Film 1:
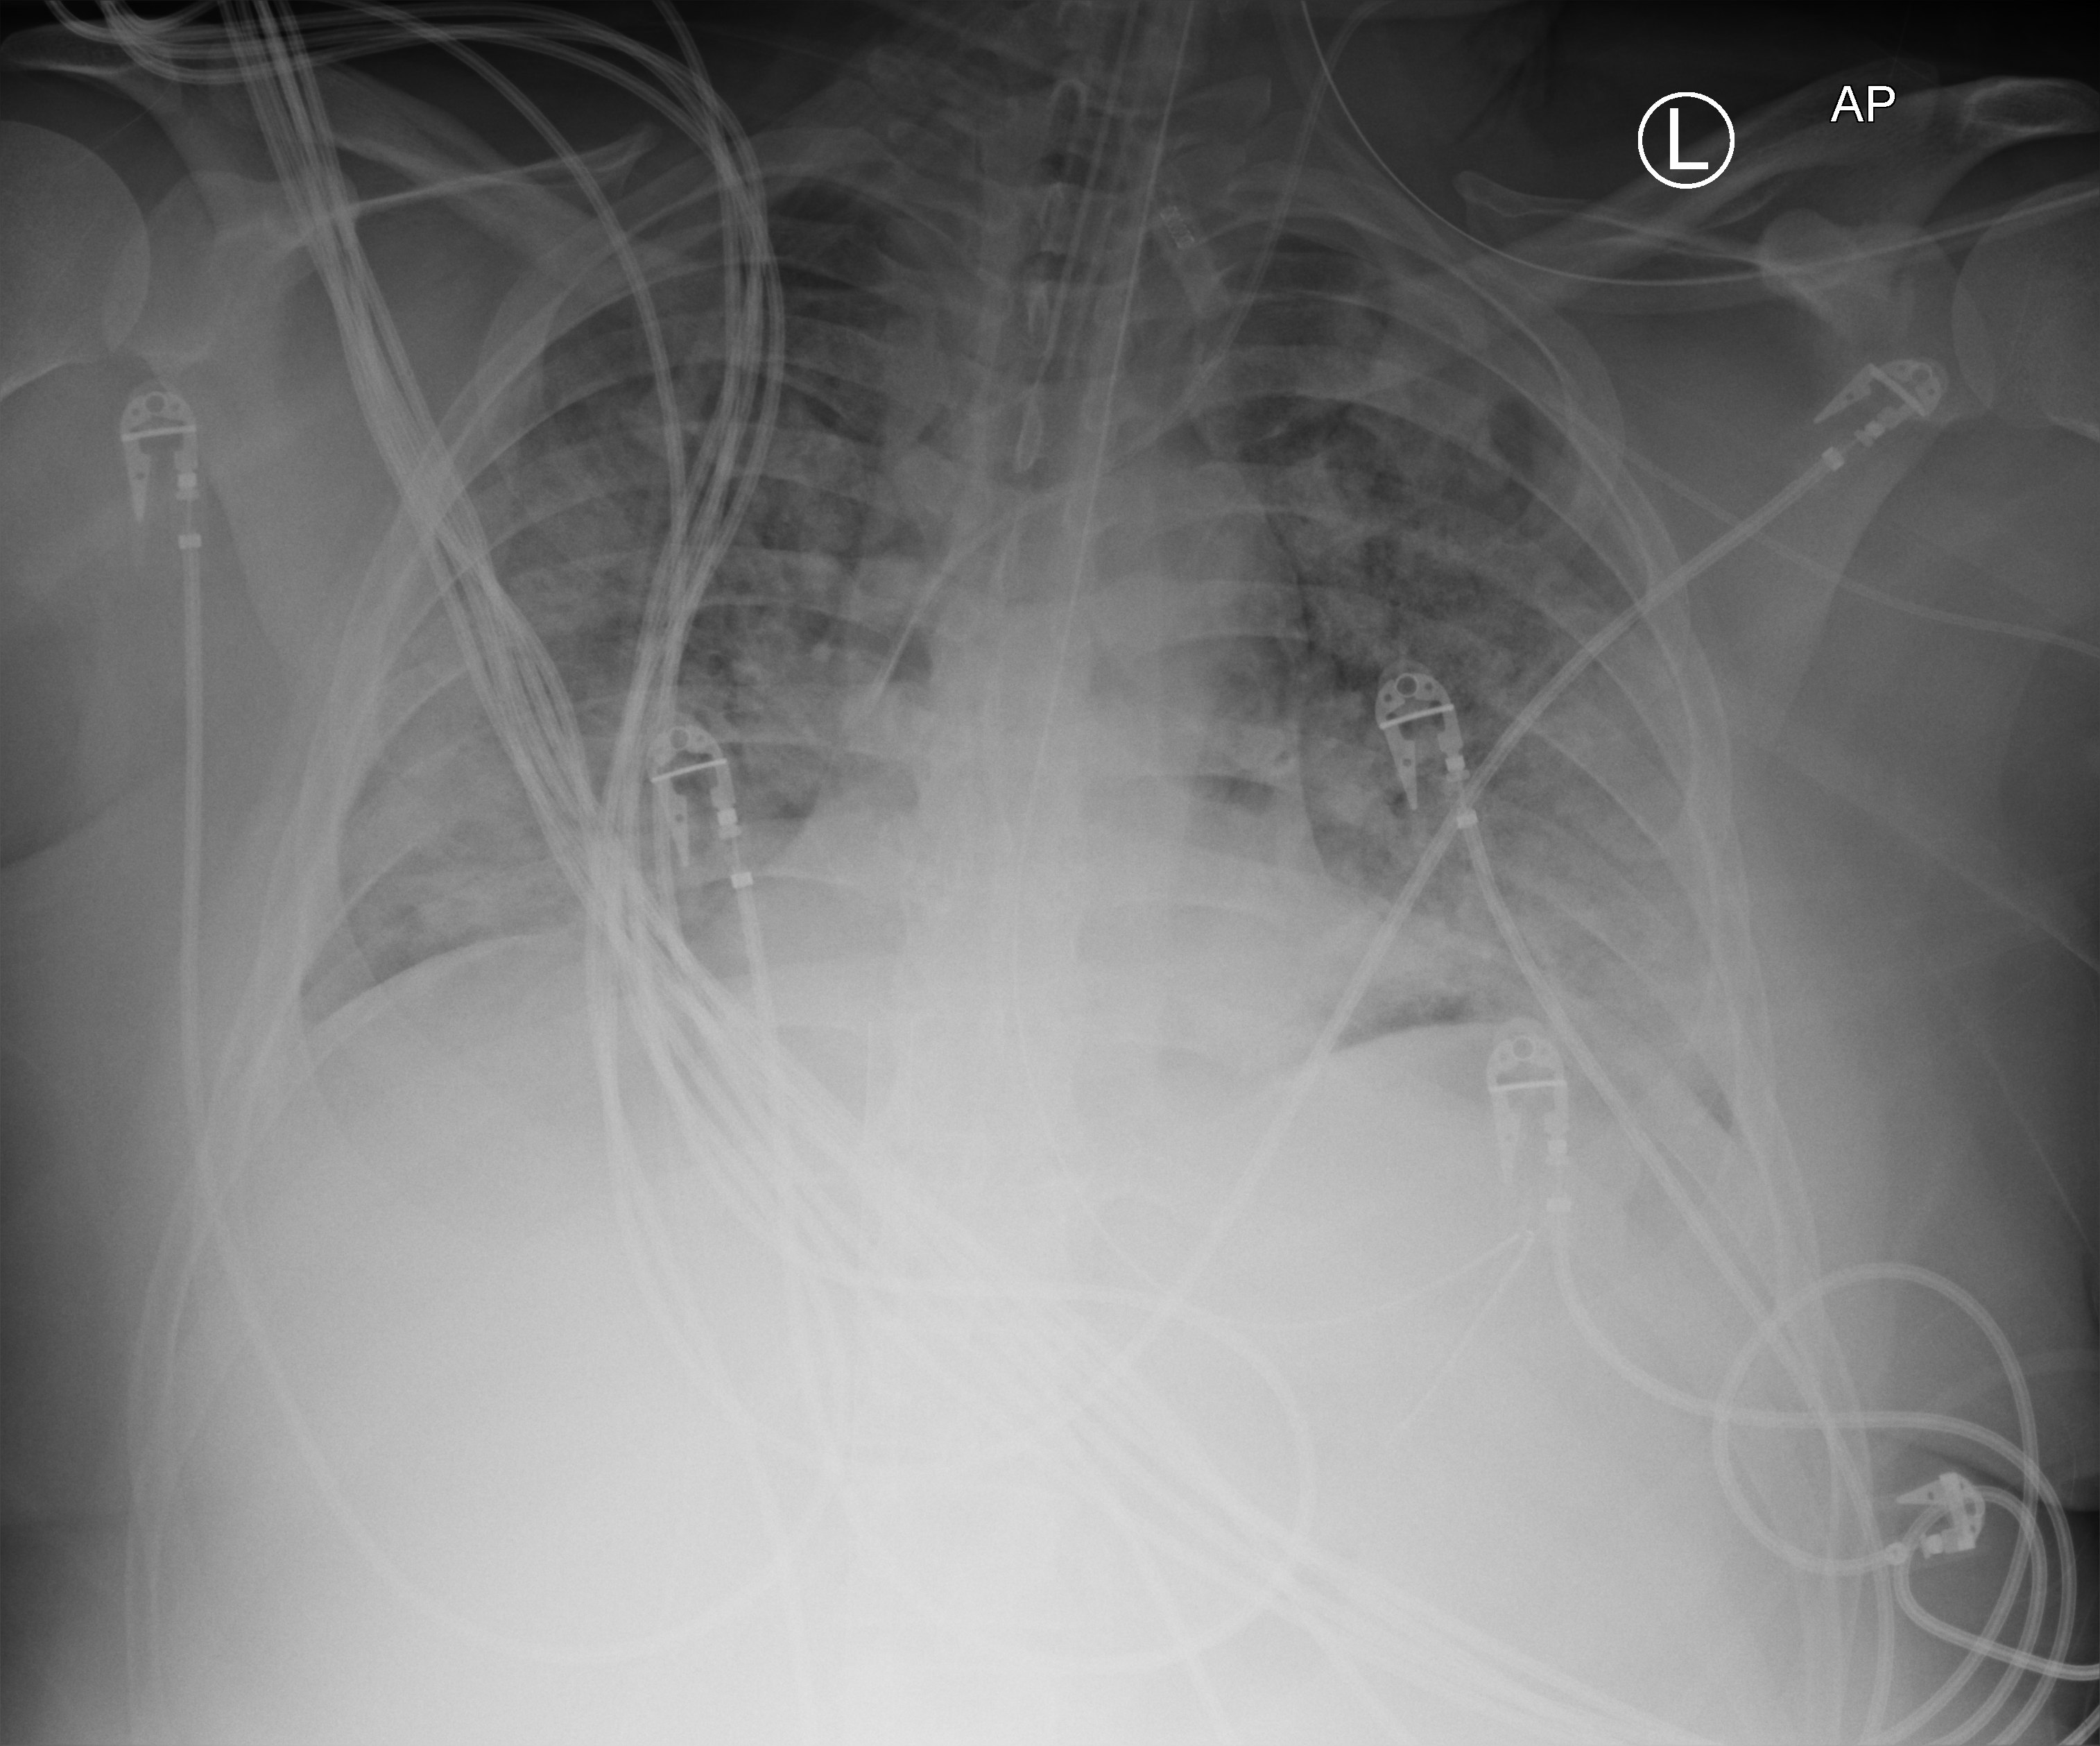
Frontal chest radiograph.
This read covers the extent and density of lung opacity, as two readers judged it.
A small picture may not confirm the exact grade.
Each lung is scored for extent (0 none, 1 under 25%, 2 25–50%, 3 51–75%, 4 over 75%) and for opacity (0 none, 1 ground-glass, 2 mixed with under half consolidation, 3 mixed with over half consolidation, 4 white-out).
{"reads": [{"right_extent": 4, "right_opacity": 3, "left_extent": 4, "left_opacity": 3}, {"right_extent": 4, "right_opacity": 3, "left_extent": 4, "left_opacity": 3}]}
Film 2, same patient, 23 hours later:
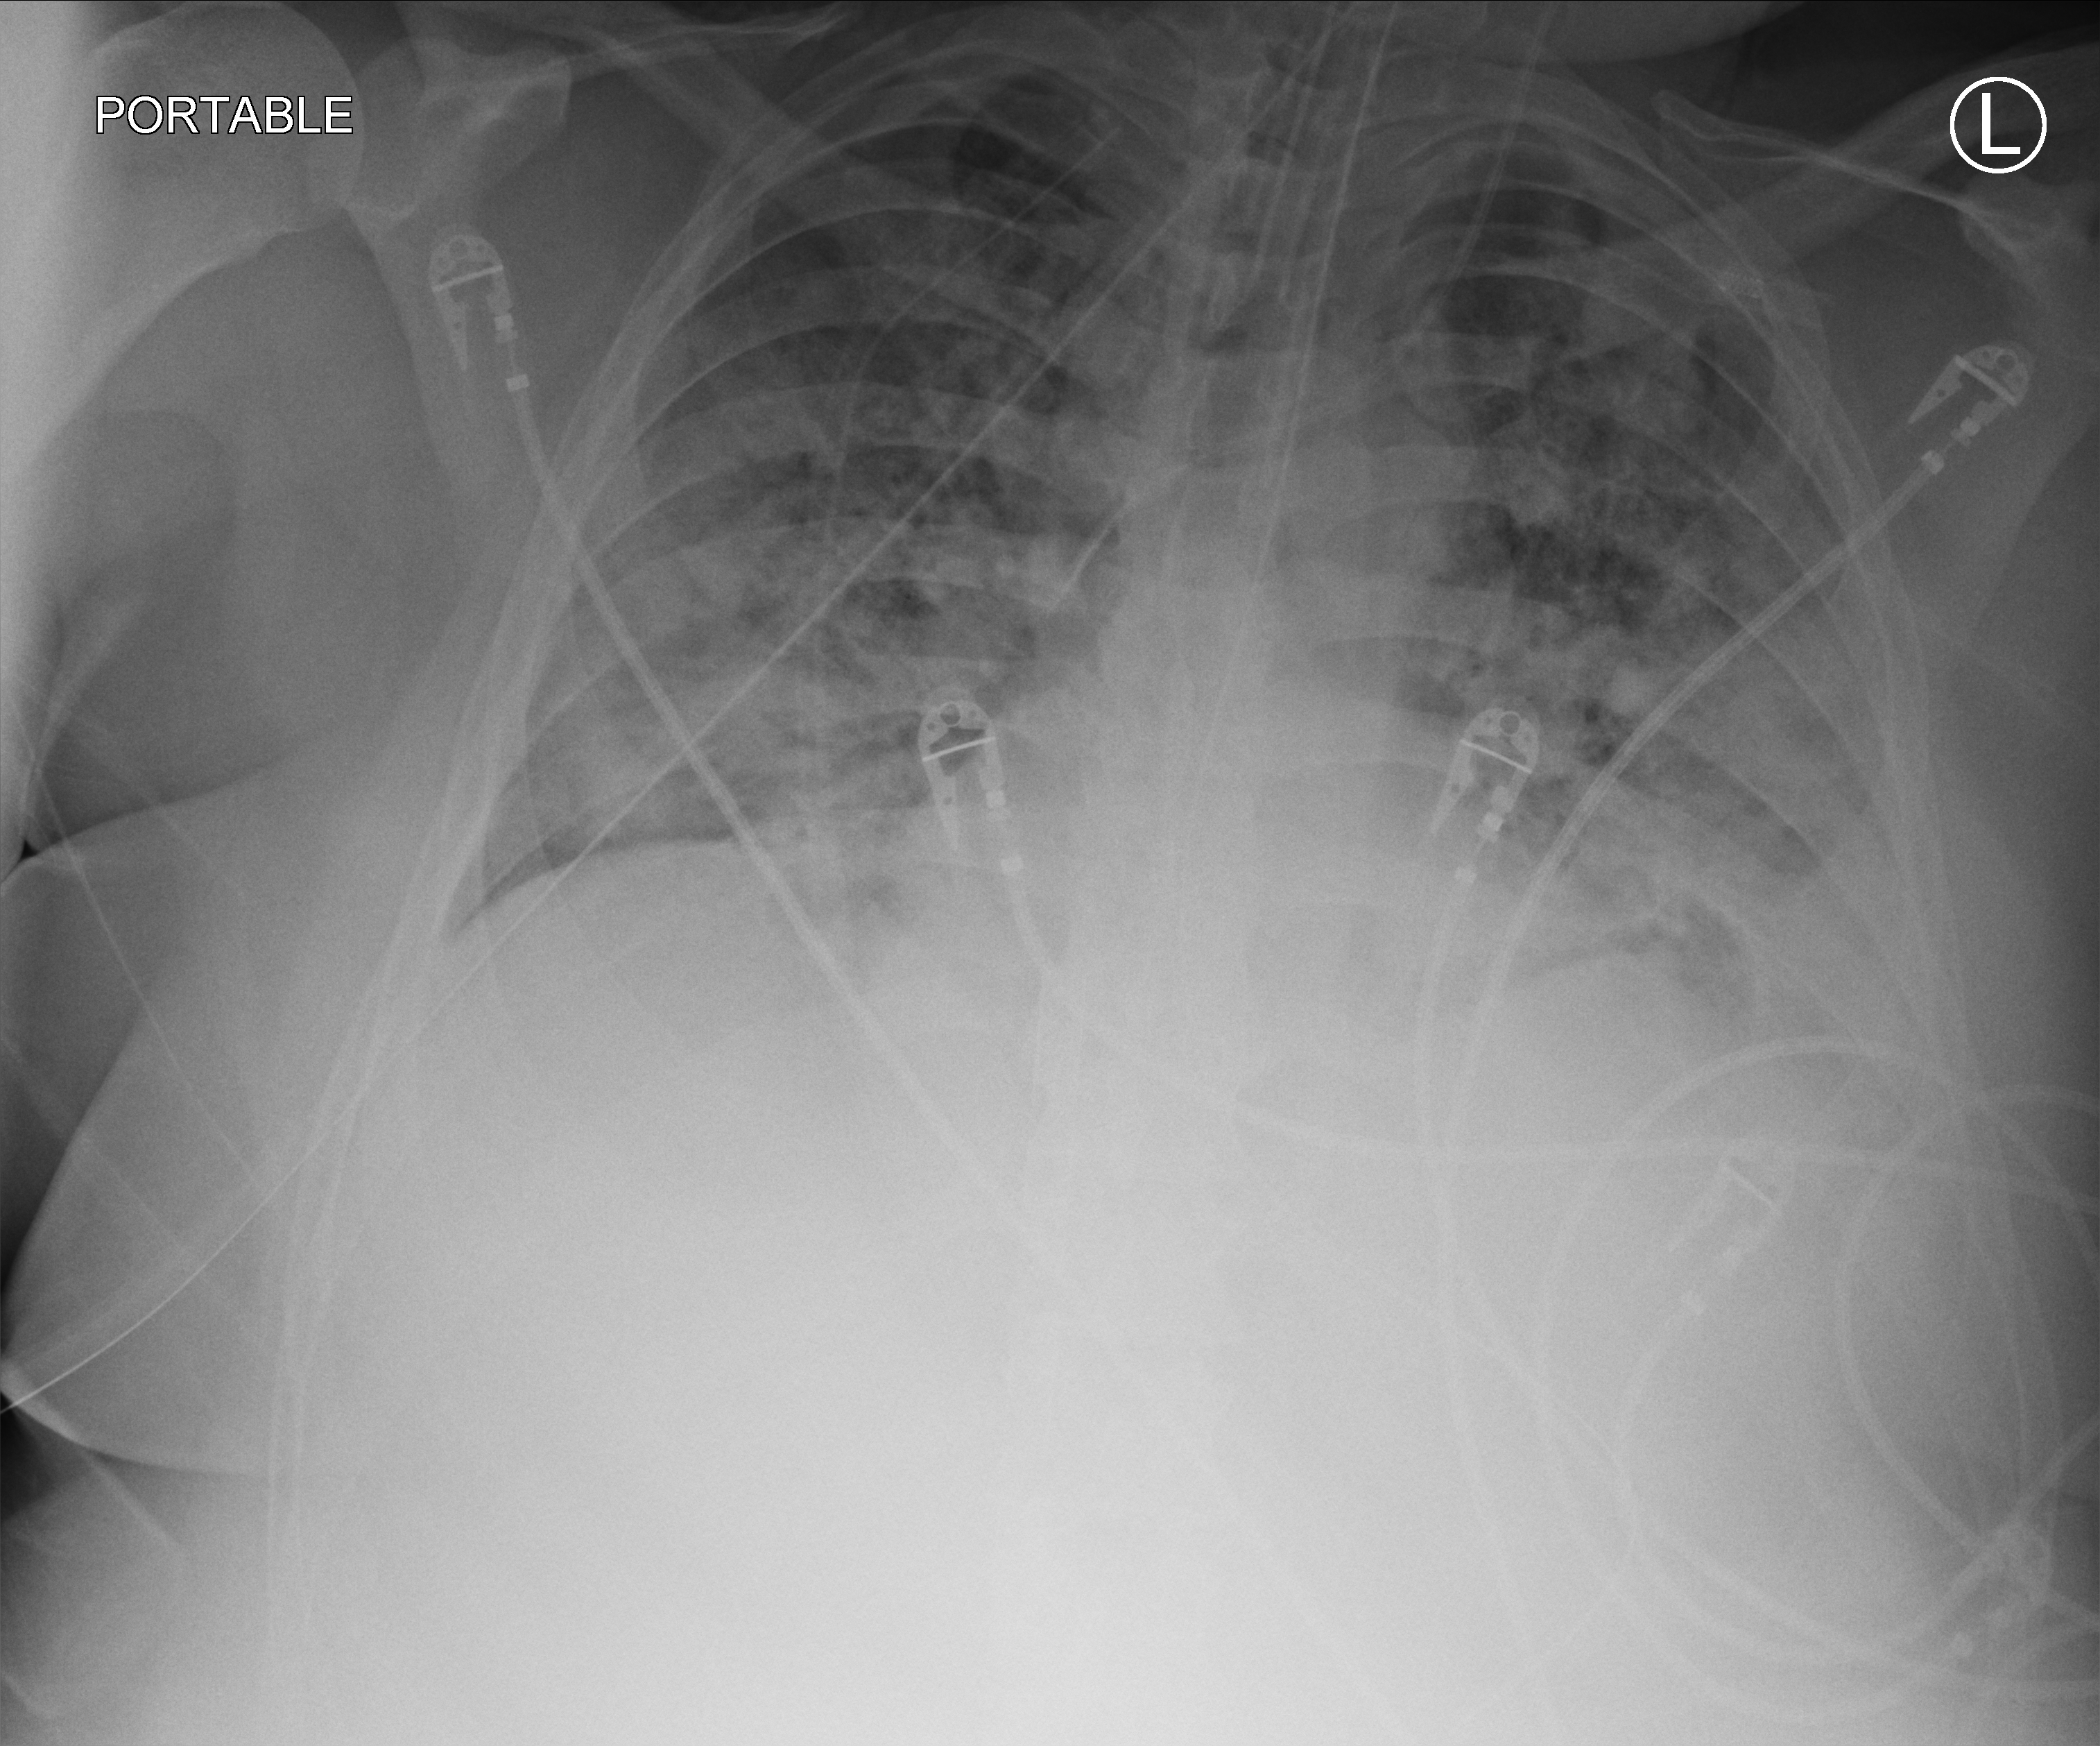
{"reads": [{"right_extent": 4, "right_opacity": 4, "left_extent": 4, "left_opacity": 4}, {"right_extent": 4, "right_opacity": 3, "left_extent": 4, "left_opacity": 3}]}
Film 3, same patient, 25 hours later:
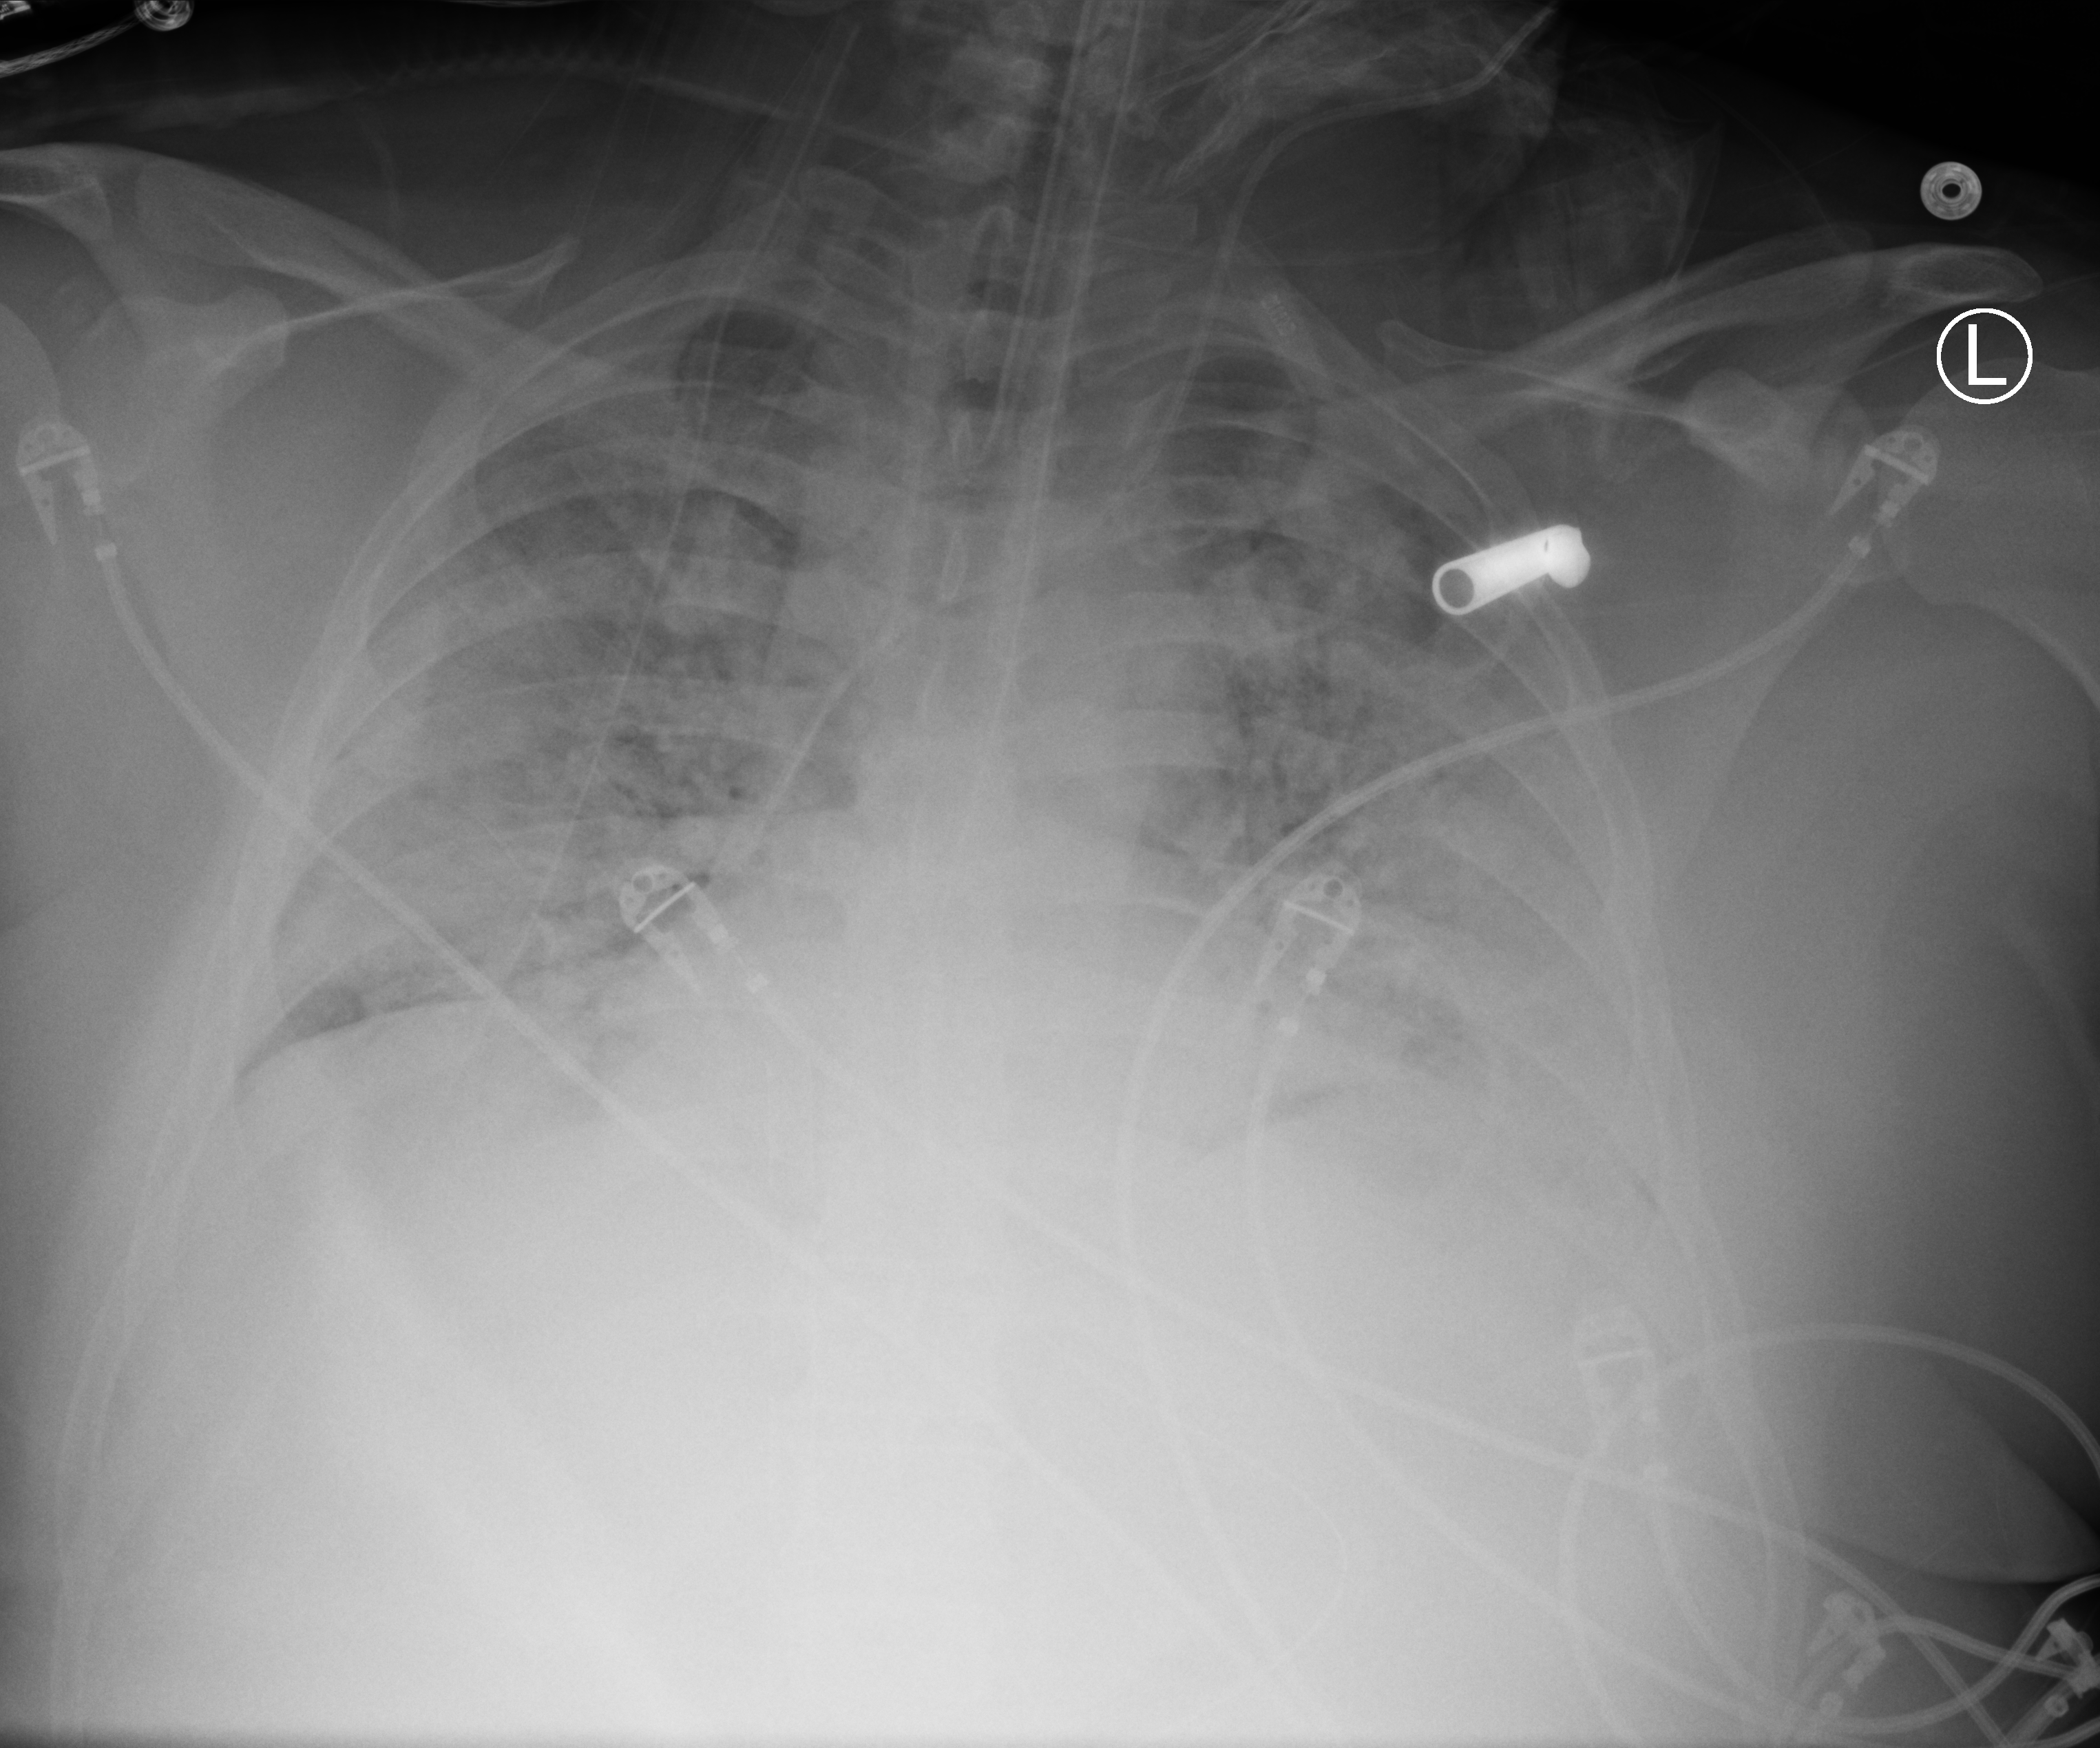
{"reads": [{"right_extent": 4, "right_opacity": 4, "left_extent": 4, "left_opacity": 4}, {"right_extent": 4, "right_opacity": 3, "left_extent": 4, "left_opacity": 4}]}
The first and last films have the same mean total extent, 8 of 8.